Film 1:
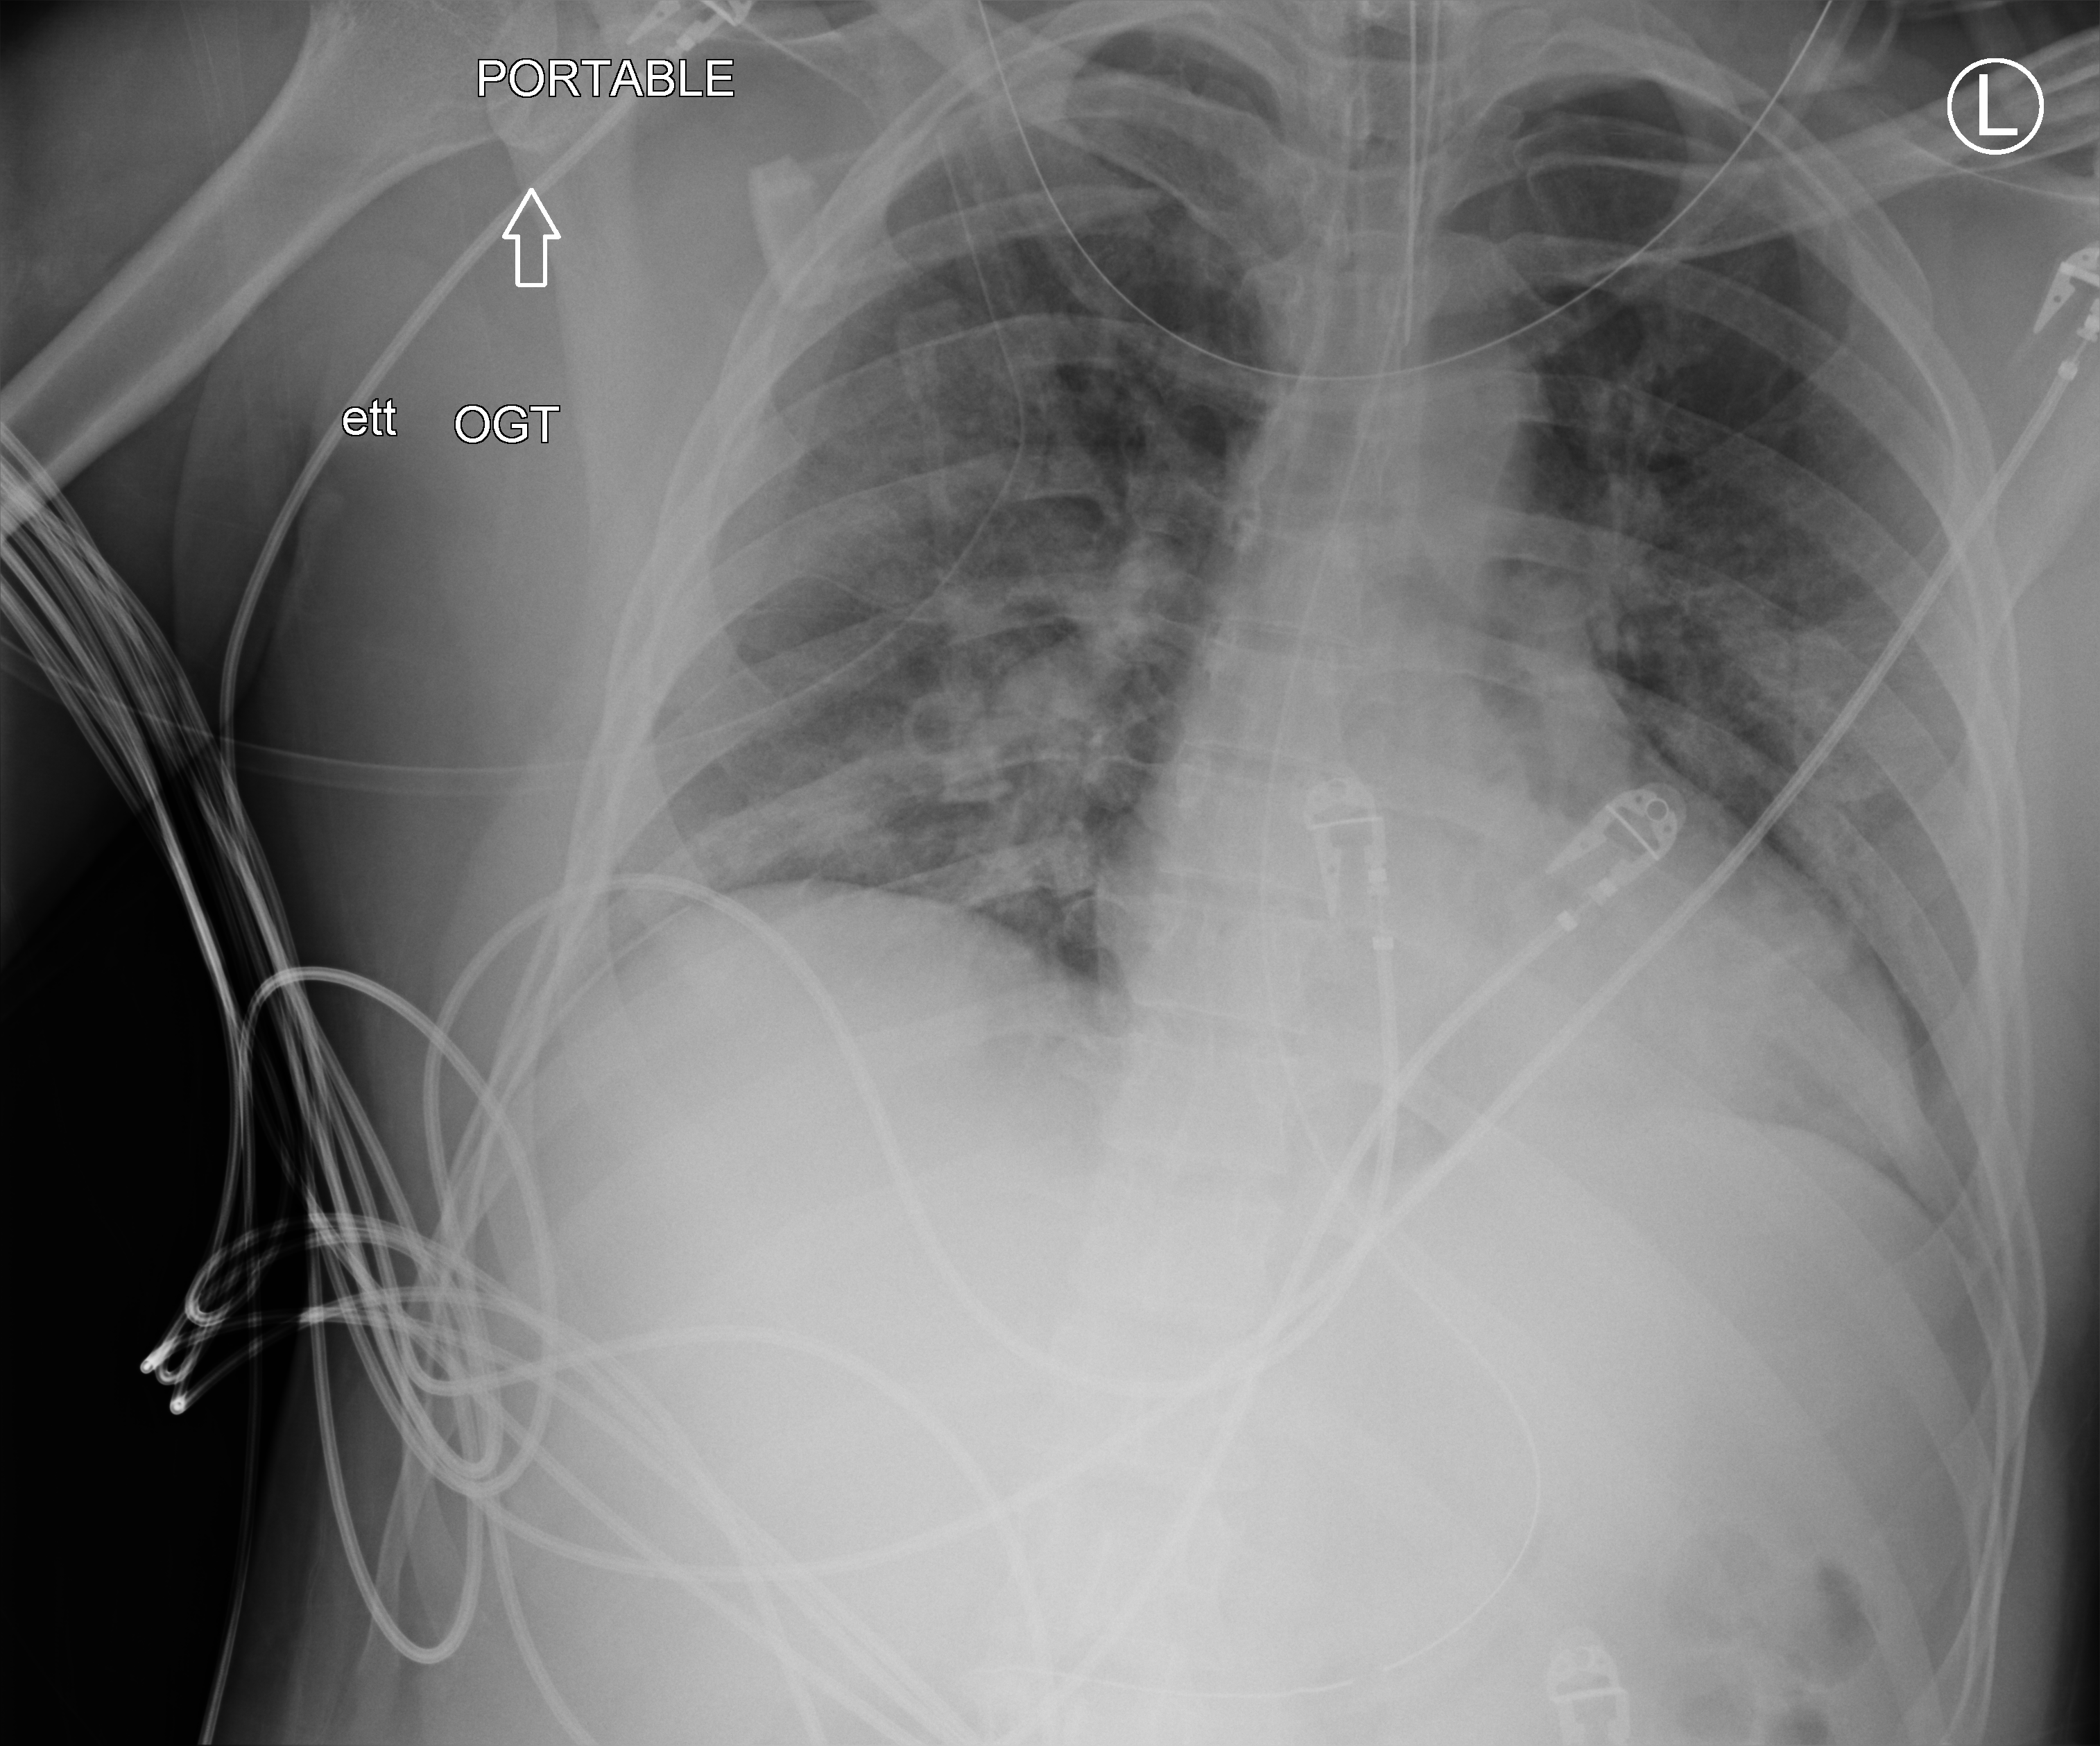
Frontal chest radiograph.
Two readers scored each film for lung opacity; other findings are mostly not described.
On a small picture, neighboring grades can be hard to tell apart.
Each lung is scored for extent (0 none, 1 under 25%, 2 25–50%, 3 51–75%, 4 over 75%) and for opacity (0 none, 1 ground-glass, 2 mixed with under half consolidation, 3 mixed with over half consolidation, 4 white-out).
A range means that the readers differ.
Right lung extent 2–3, opacity 1; left lung extent 2, opacity 1–2. Mean totals: extent 4.5 of 8, opacity 2.5 of 8.
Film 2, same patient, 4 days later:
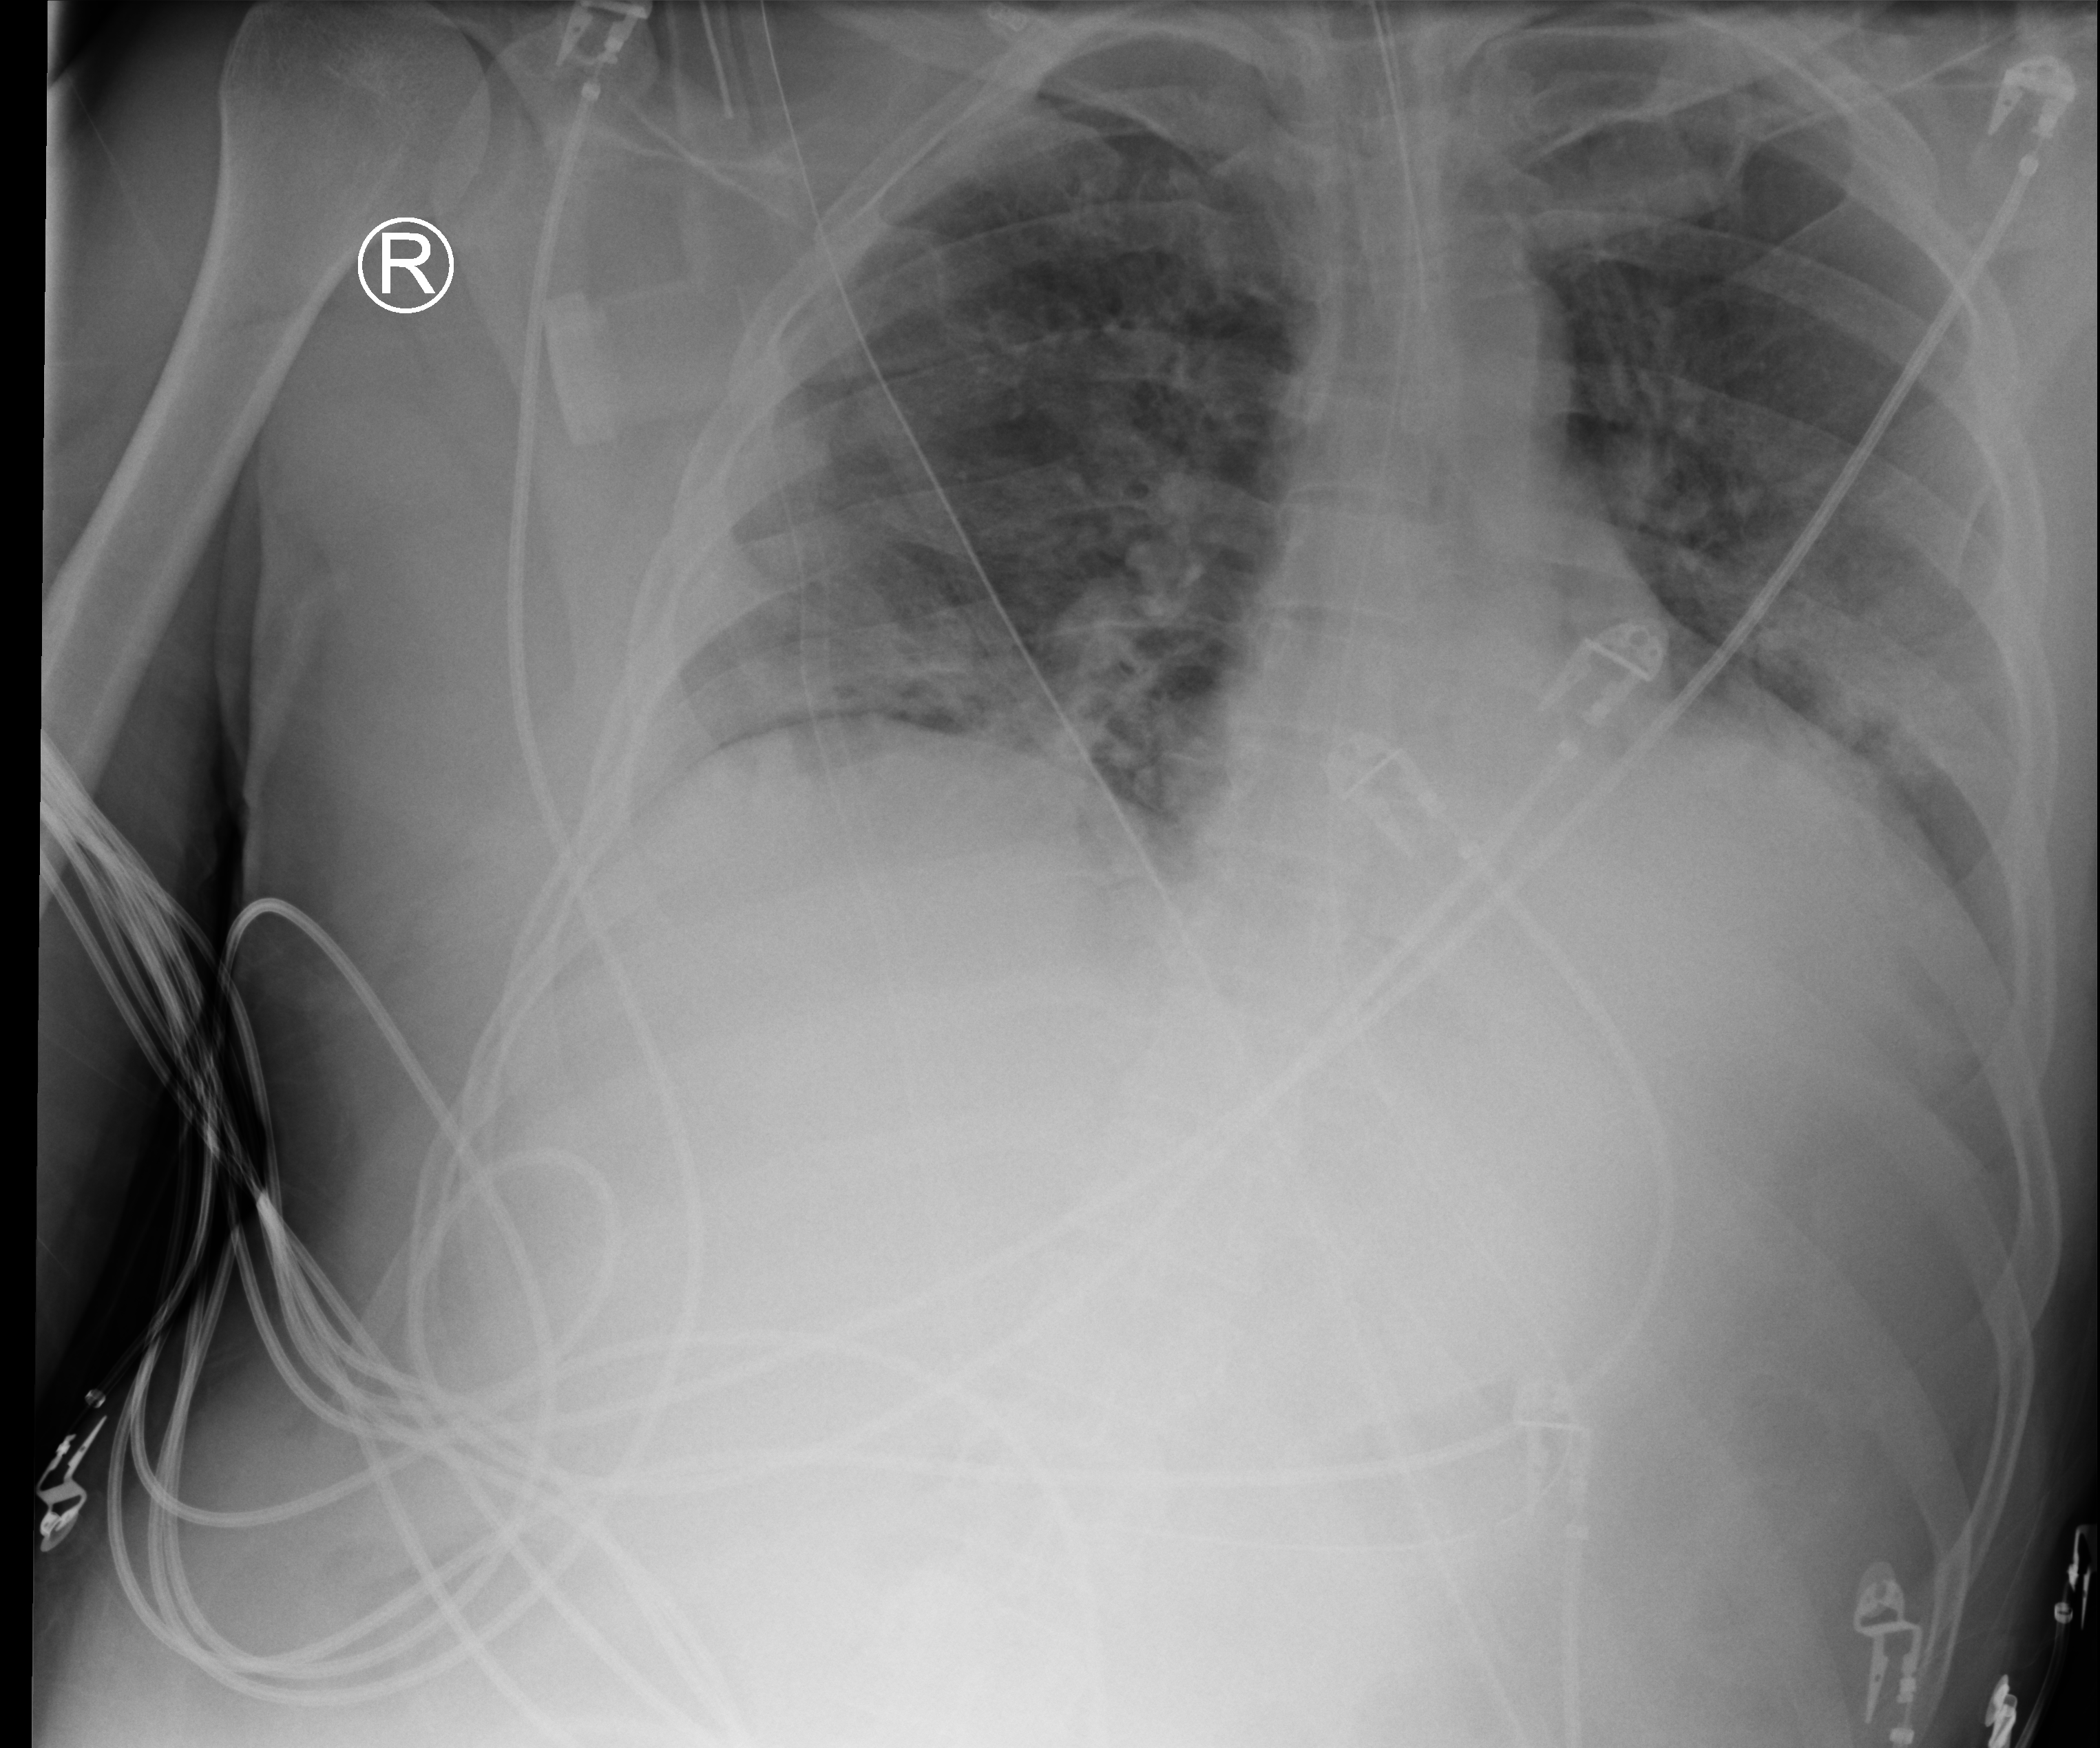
Right lung extent 2, opacity 1–2; left lung extent 2, opacity 1–2. Mean totals: extent 4 of 8, opacity 3 of 8.
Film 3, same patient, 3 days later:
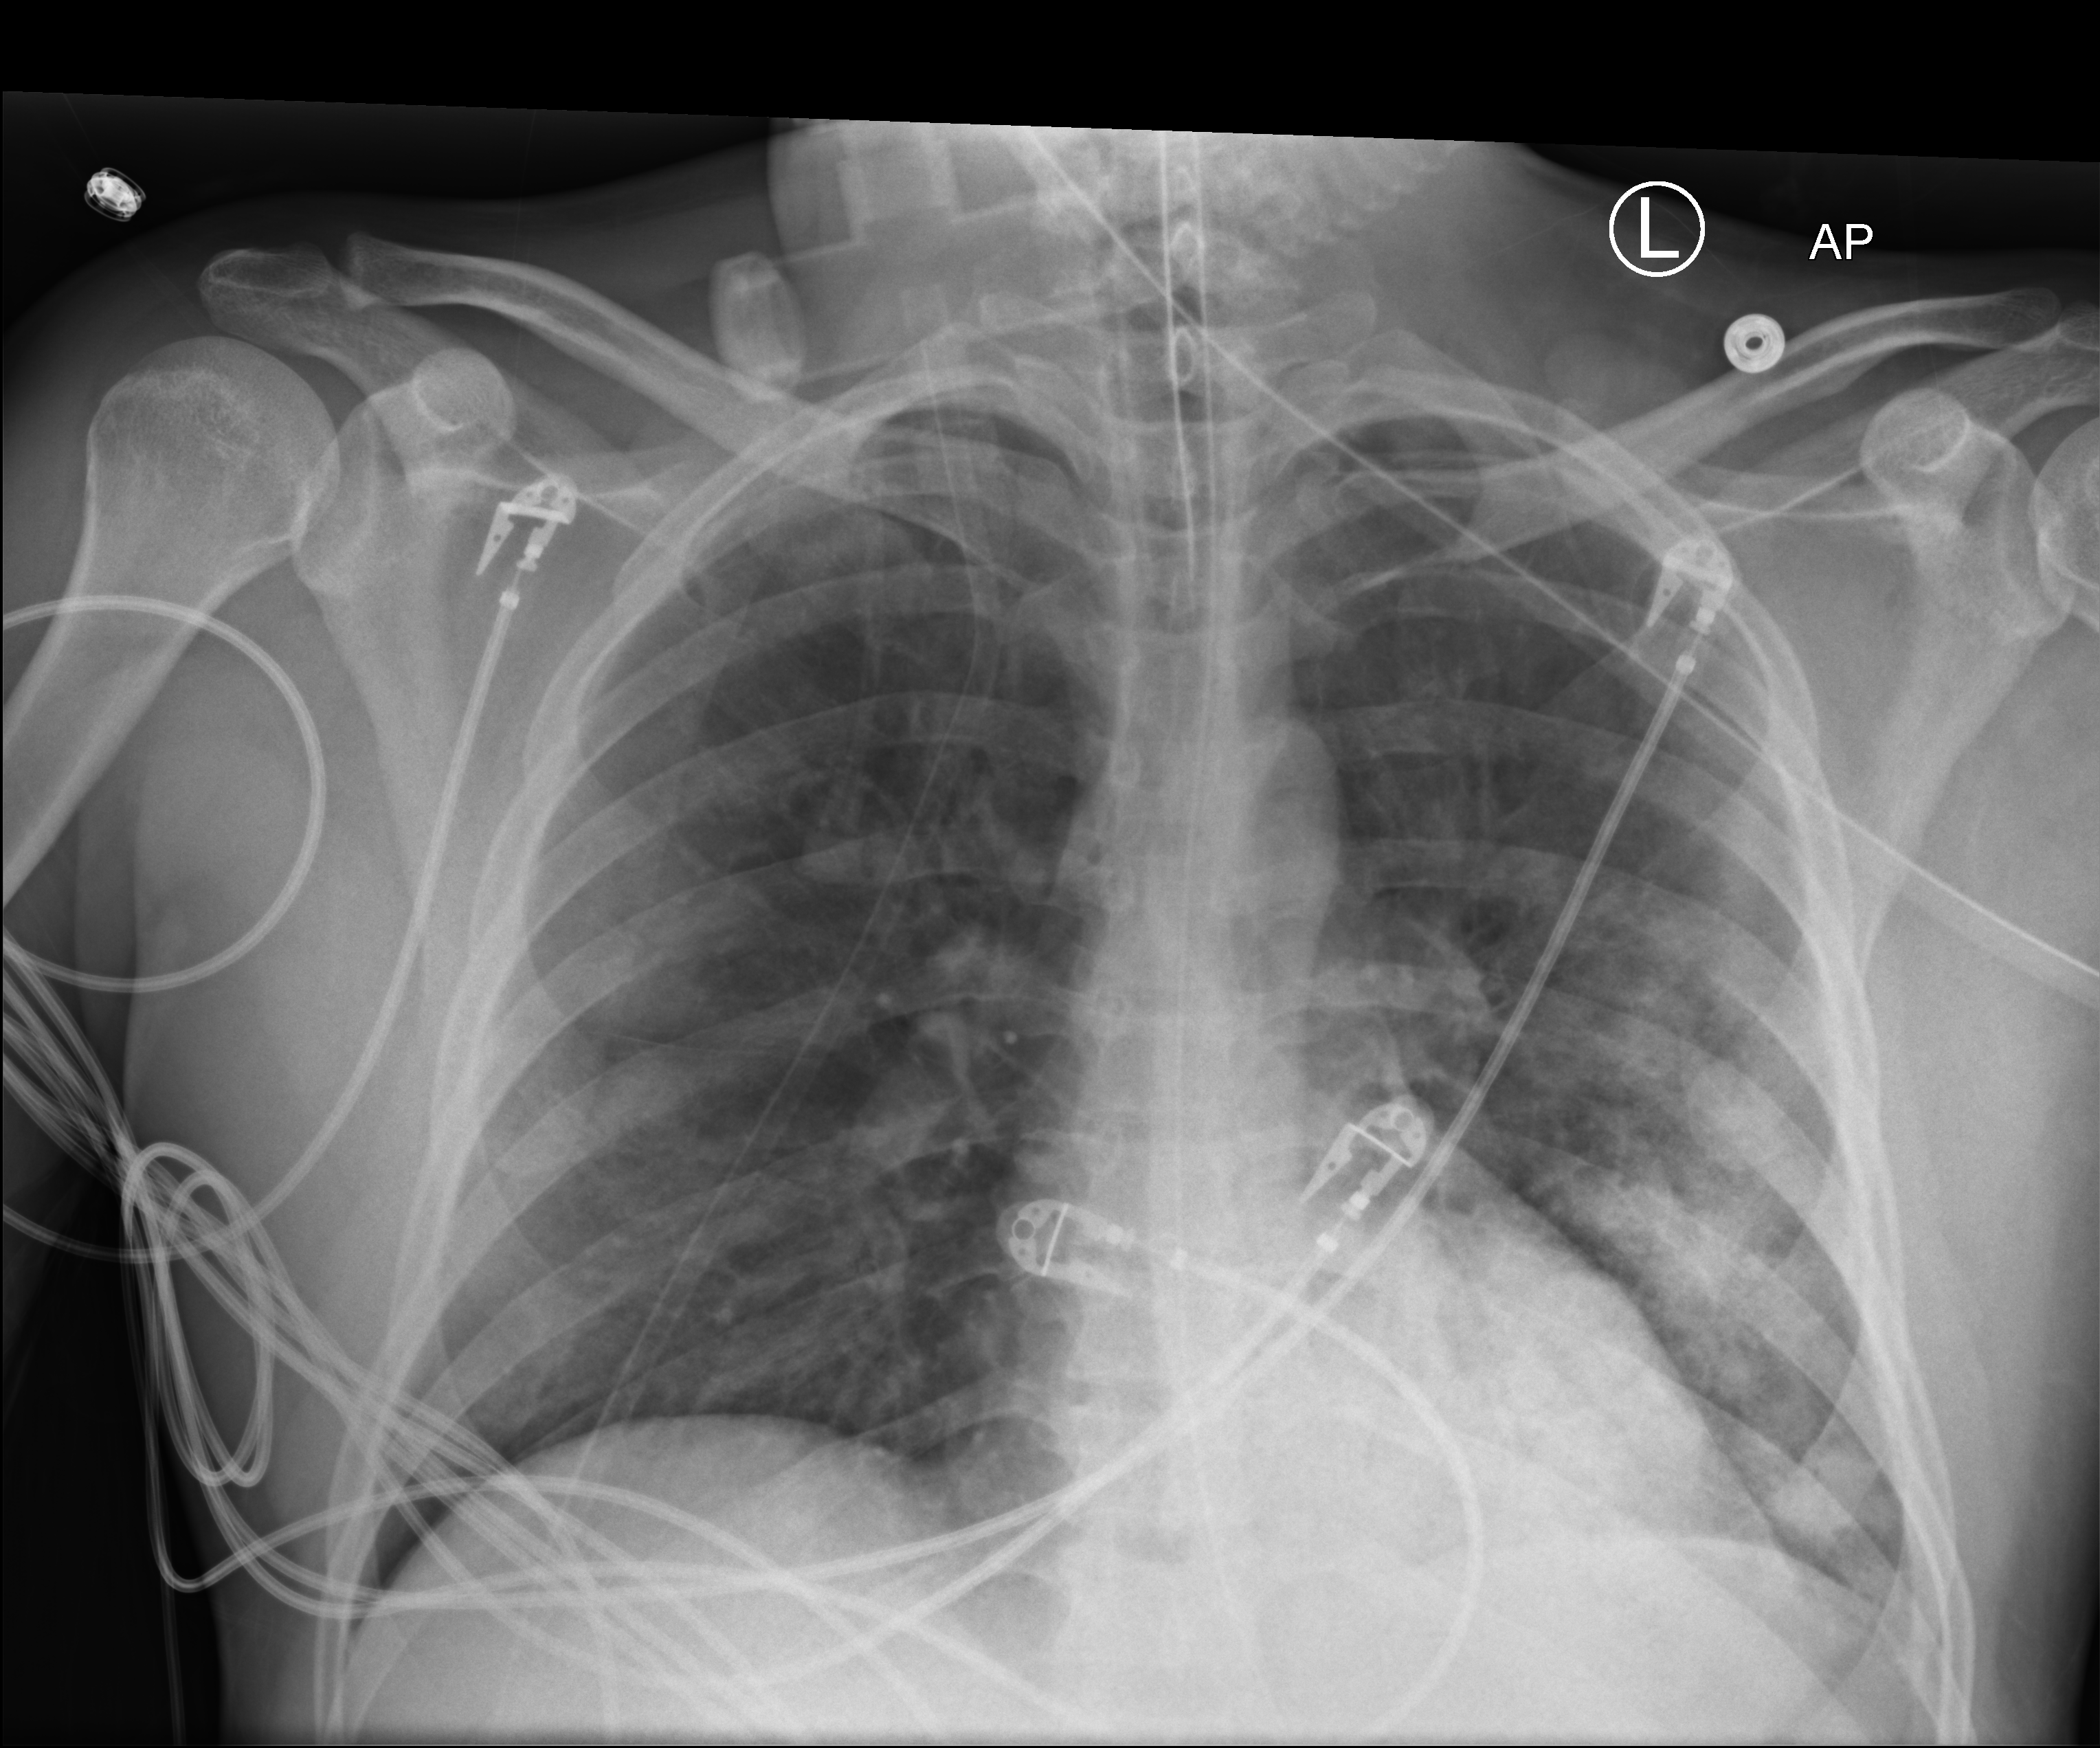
Right lung extent 1–2, opacity 1; left lung extent 2, opacity 1–3. Mean totals: extent 3.5 of 8, opacity 3 of 8.
Mean total extent fell from 4.5 of 8 on the first film to 3.5 on the last.